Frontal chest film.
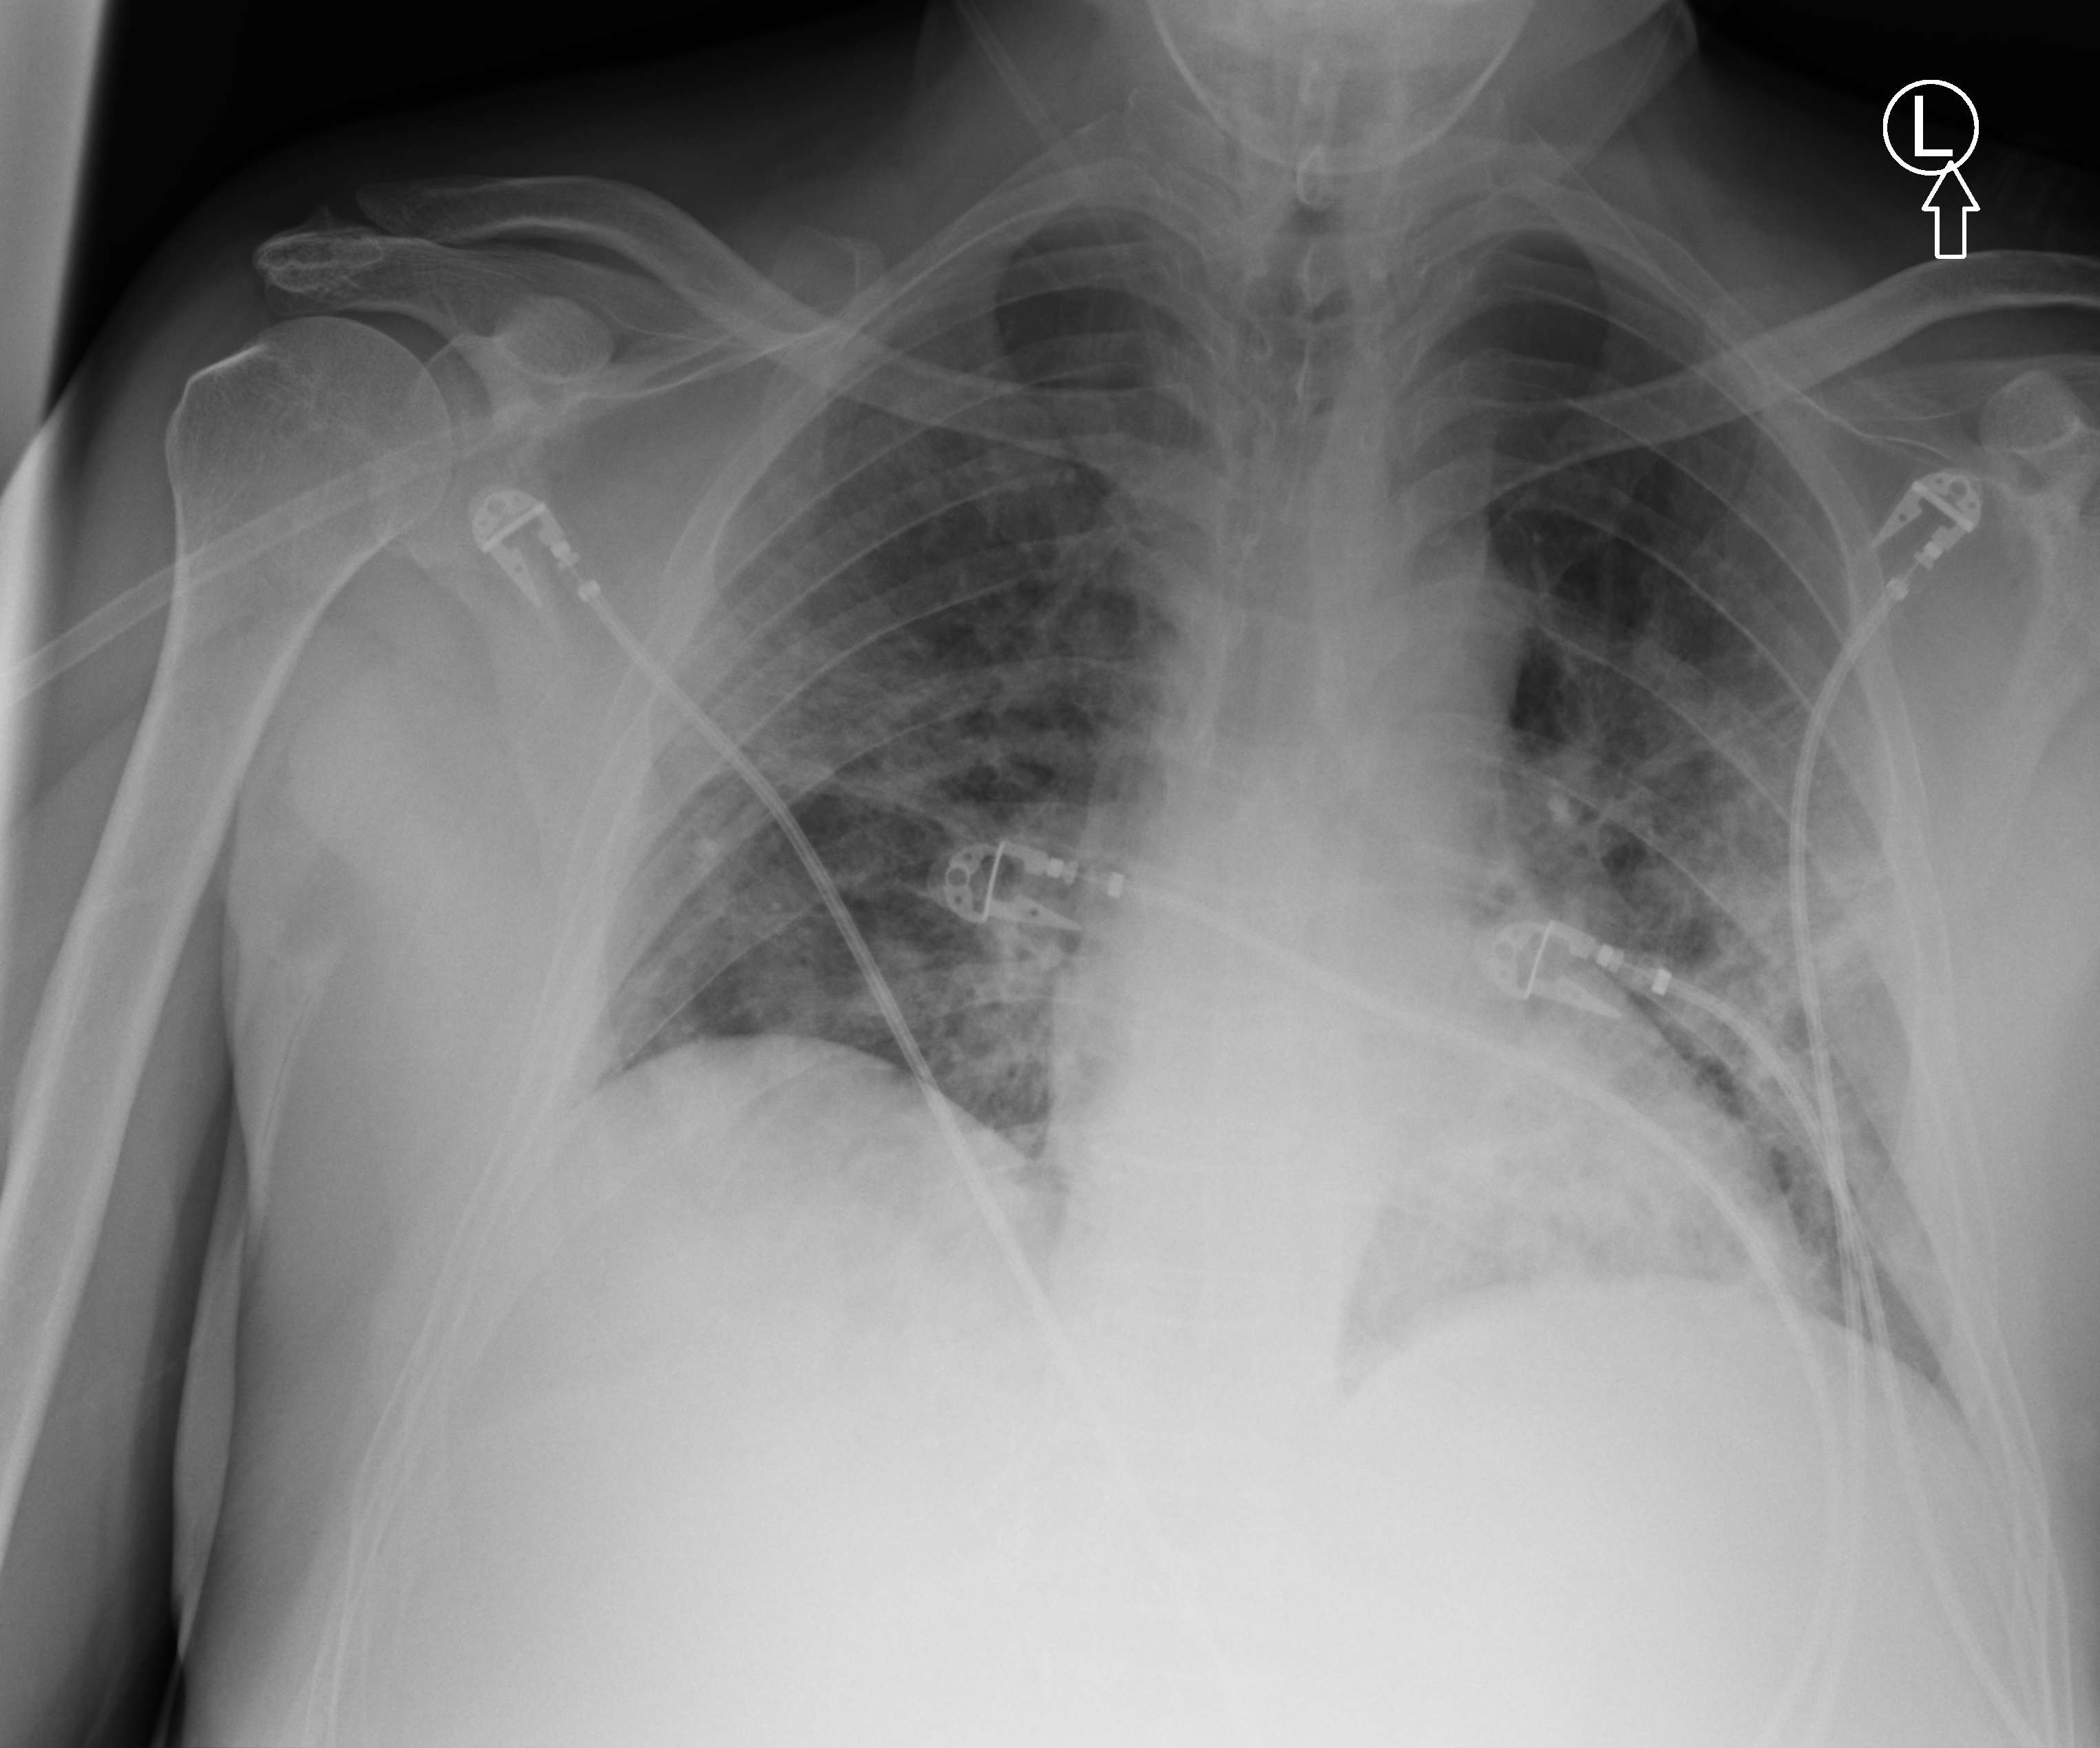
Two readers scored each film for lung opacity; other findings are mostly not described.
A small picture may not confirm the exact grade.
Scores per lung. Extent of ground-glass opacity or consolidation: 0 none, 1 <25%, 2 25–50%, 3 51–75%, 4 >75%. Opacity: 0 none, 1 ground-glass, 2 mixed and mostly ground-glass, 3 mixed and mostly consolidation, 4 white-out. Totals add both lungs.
Reader 1: extent right 3, left 3 (total 6); opacity right 2, left 3 (total 5).
Reader 2: extent right 3, left 3 (total 6); opacity right 2, left 2 (total 4).